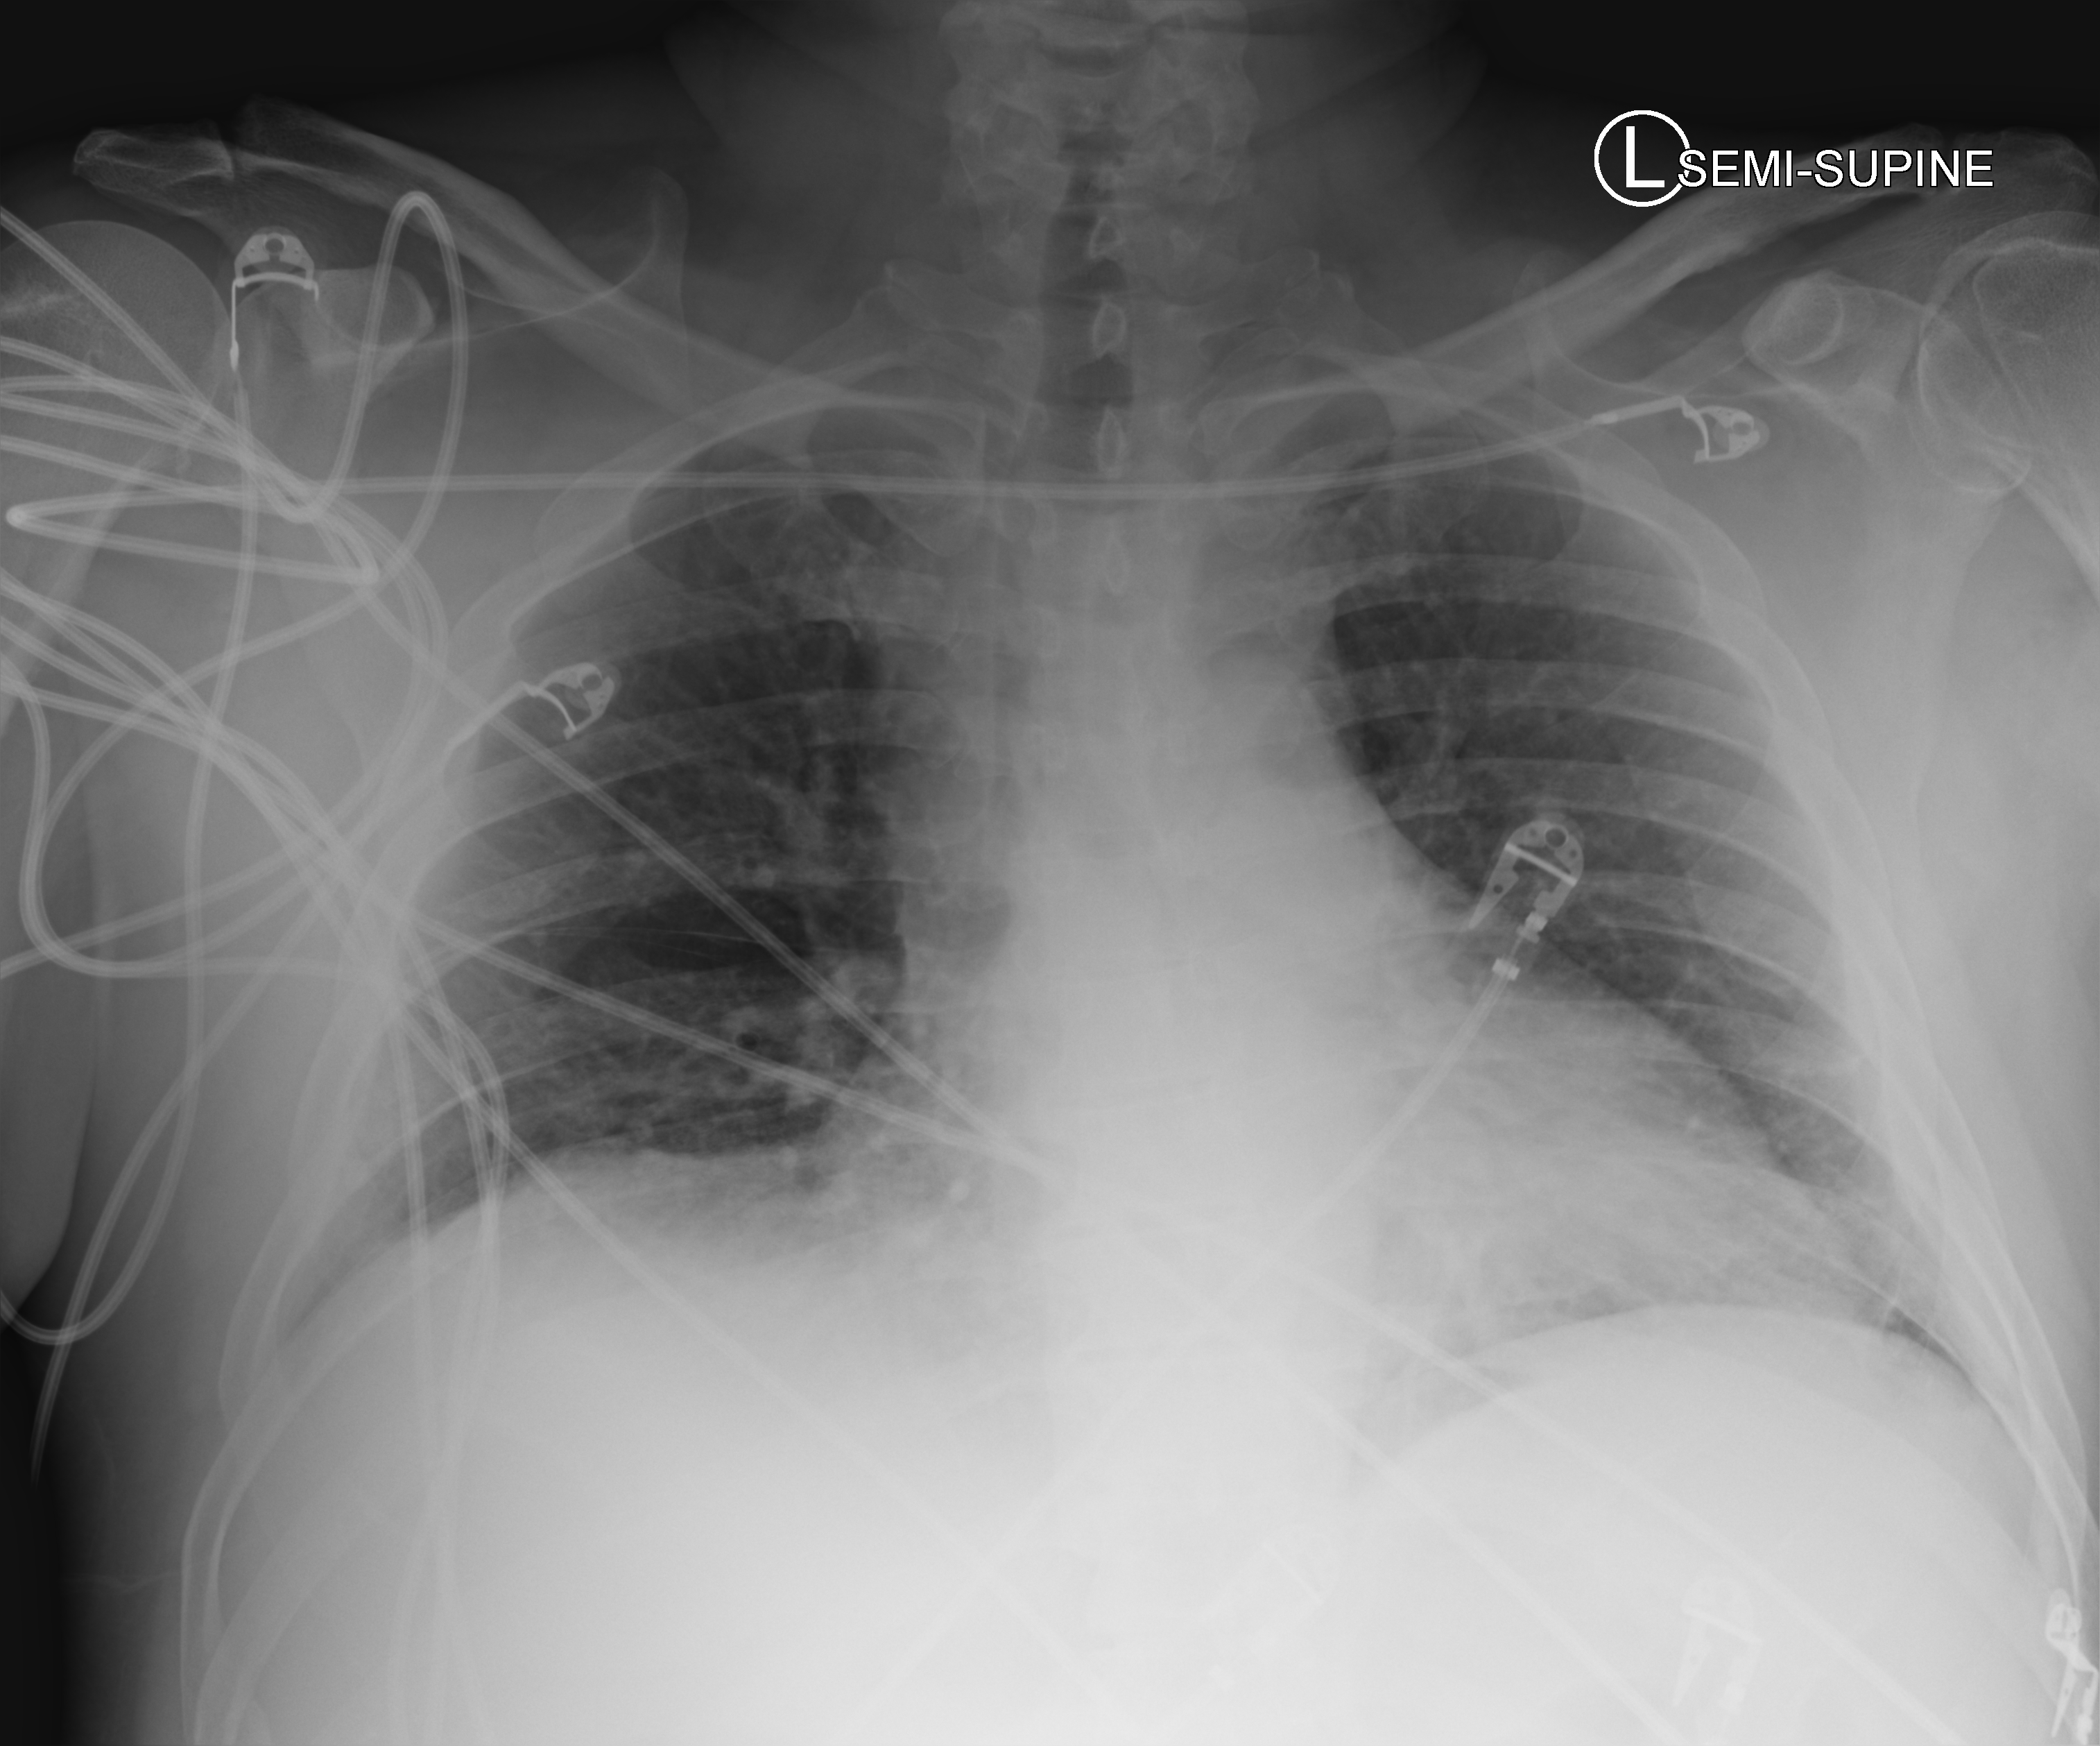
Frontal chest radiograph.
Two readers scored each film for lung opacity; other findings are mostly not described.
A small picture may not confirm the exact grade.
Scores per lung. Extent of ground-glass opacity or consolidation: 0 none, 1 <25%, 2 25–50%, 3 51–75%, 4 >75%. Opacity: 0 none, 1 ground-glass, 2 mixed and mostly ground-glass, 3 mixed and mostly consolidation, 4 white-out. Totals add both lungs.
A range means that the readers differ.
Right lung extent 0–1, opacity 0–1; left lung extent 1, opacity 1. Mean totals: extent 1.5 of 8, opacity 1.5 of 8.